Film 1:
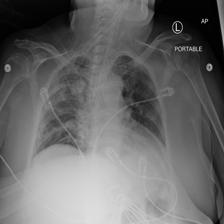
Frontal chest film.
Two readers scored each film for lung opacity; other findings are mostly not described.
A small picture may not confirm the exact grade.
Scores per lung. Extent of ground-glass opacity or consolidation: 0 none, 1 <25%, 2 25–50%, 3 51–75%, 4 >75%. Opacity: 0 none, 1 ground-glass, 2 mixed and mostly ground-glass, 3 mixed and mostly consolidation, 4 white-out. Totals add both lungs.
Reader 1: extent right 1, left 1 (total 2); opacity right 2, left 2 (total 4).
Reader 2: extent right 3, left 1 (total 4); opacity right 2, left 2 (total 4).
Note: bibasilar patchy opacities.
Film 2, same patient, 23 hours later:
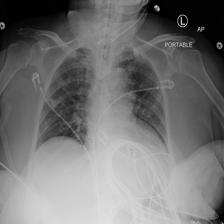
Reader 1: extent right 0, left 1 (total 1); opacity right 0, left 2 (total 2).
Reader 2: extent right 2, left 1 (total 3); opacity right 2, left 2 (total 4).
From the first film to the last, mean total extent fell from 3 to 2 of 8.